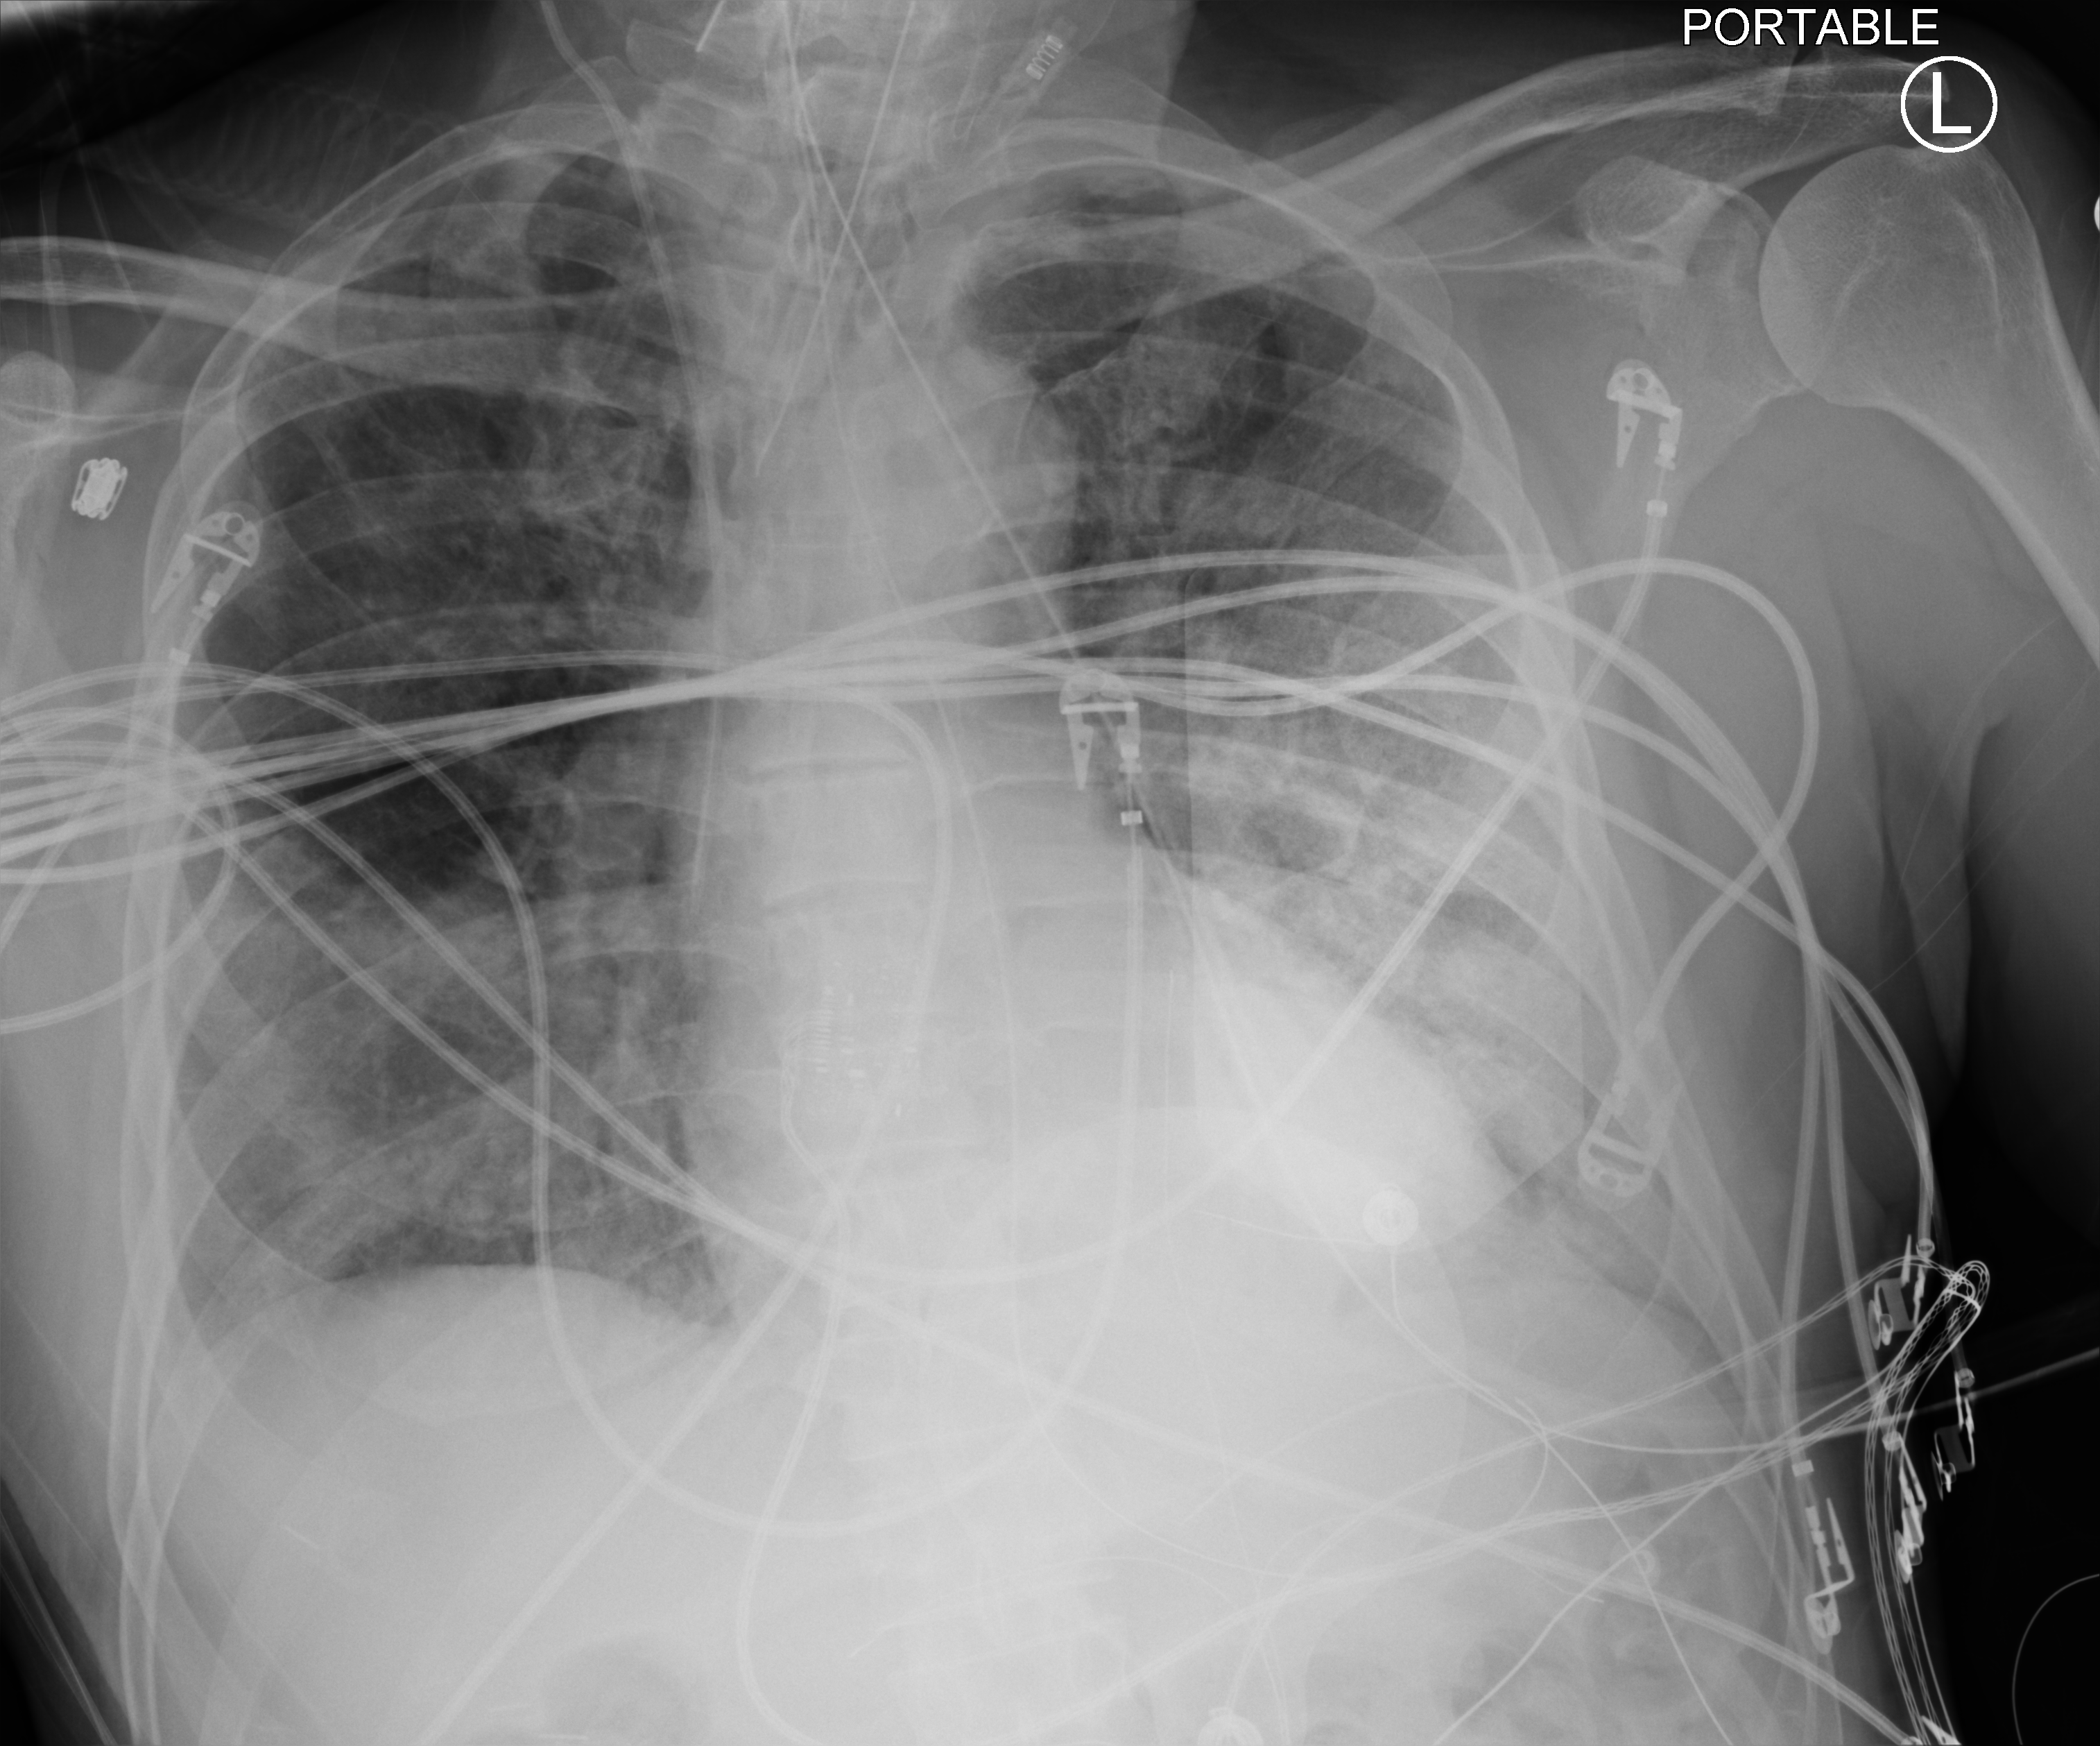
Frontal chest film.
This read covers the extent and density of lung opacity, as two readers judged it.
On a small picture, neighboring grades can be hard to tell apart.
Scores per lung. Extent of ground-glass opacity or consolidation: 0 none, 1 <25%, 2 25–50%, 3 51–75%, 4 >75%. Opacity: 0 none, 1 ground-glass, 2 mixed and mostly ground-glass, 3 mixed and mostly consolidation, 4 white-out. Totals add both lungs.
Reader 1: extent right 3, left 3 (total 6); opacity right 1, left 1 (total 2).
Reader 2: extent right 4, left 4 (total 8); opacity right 2, left 2 (total 4).